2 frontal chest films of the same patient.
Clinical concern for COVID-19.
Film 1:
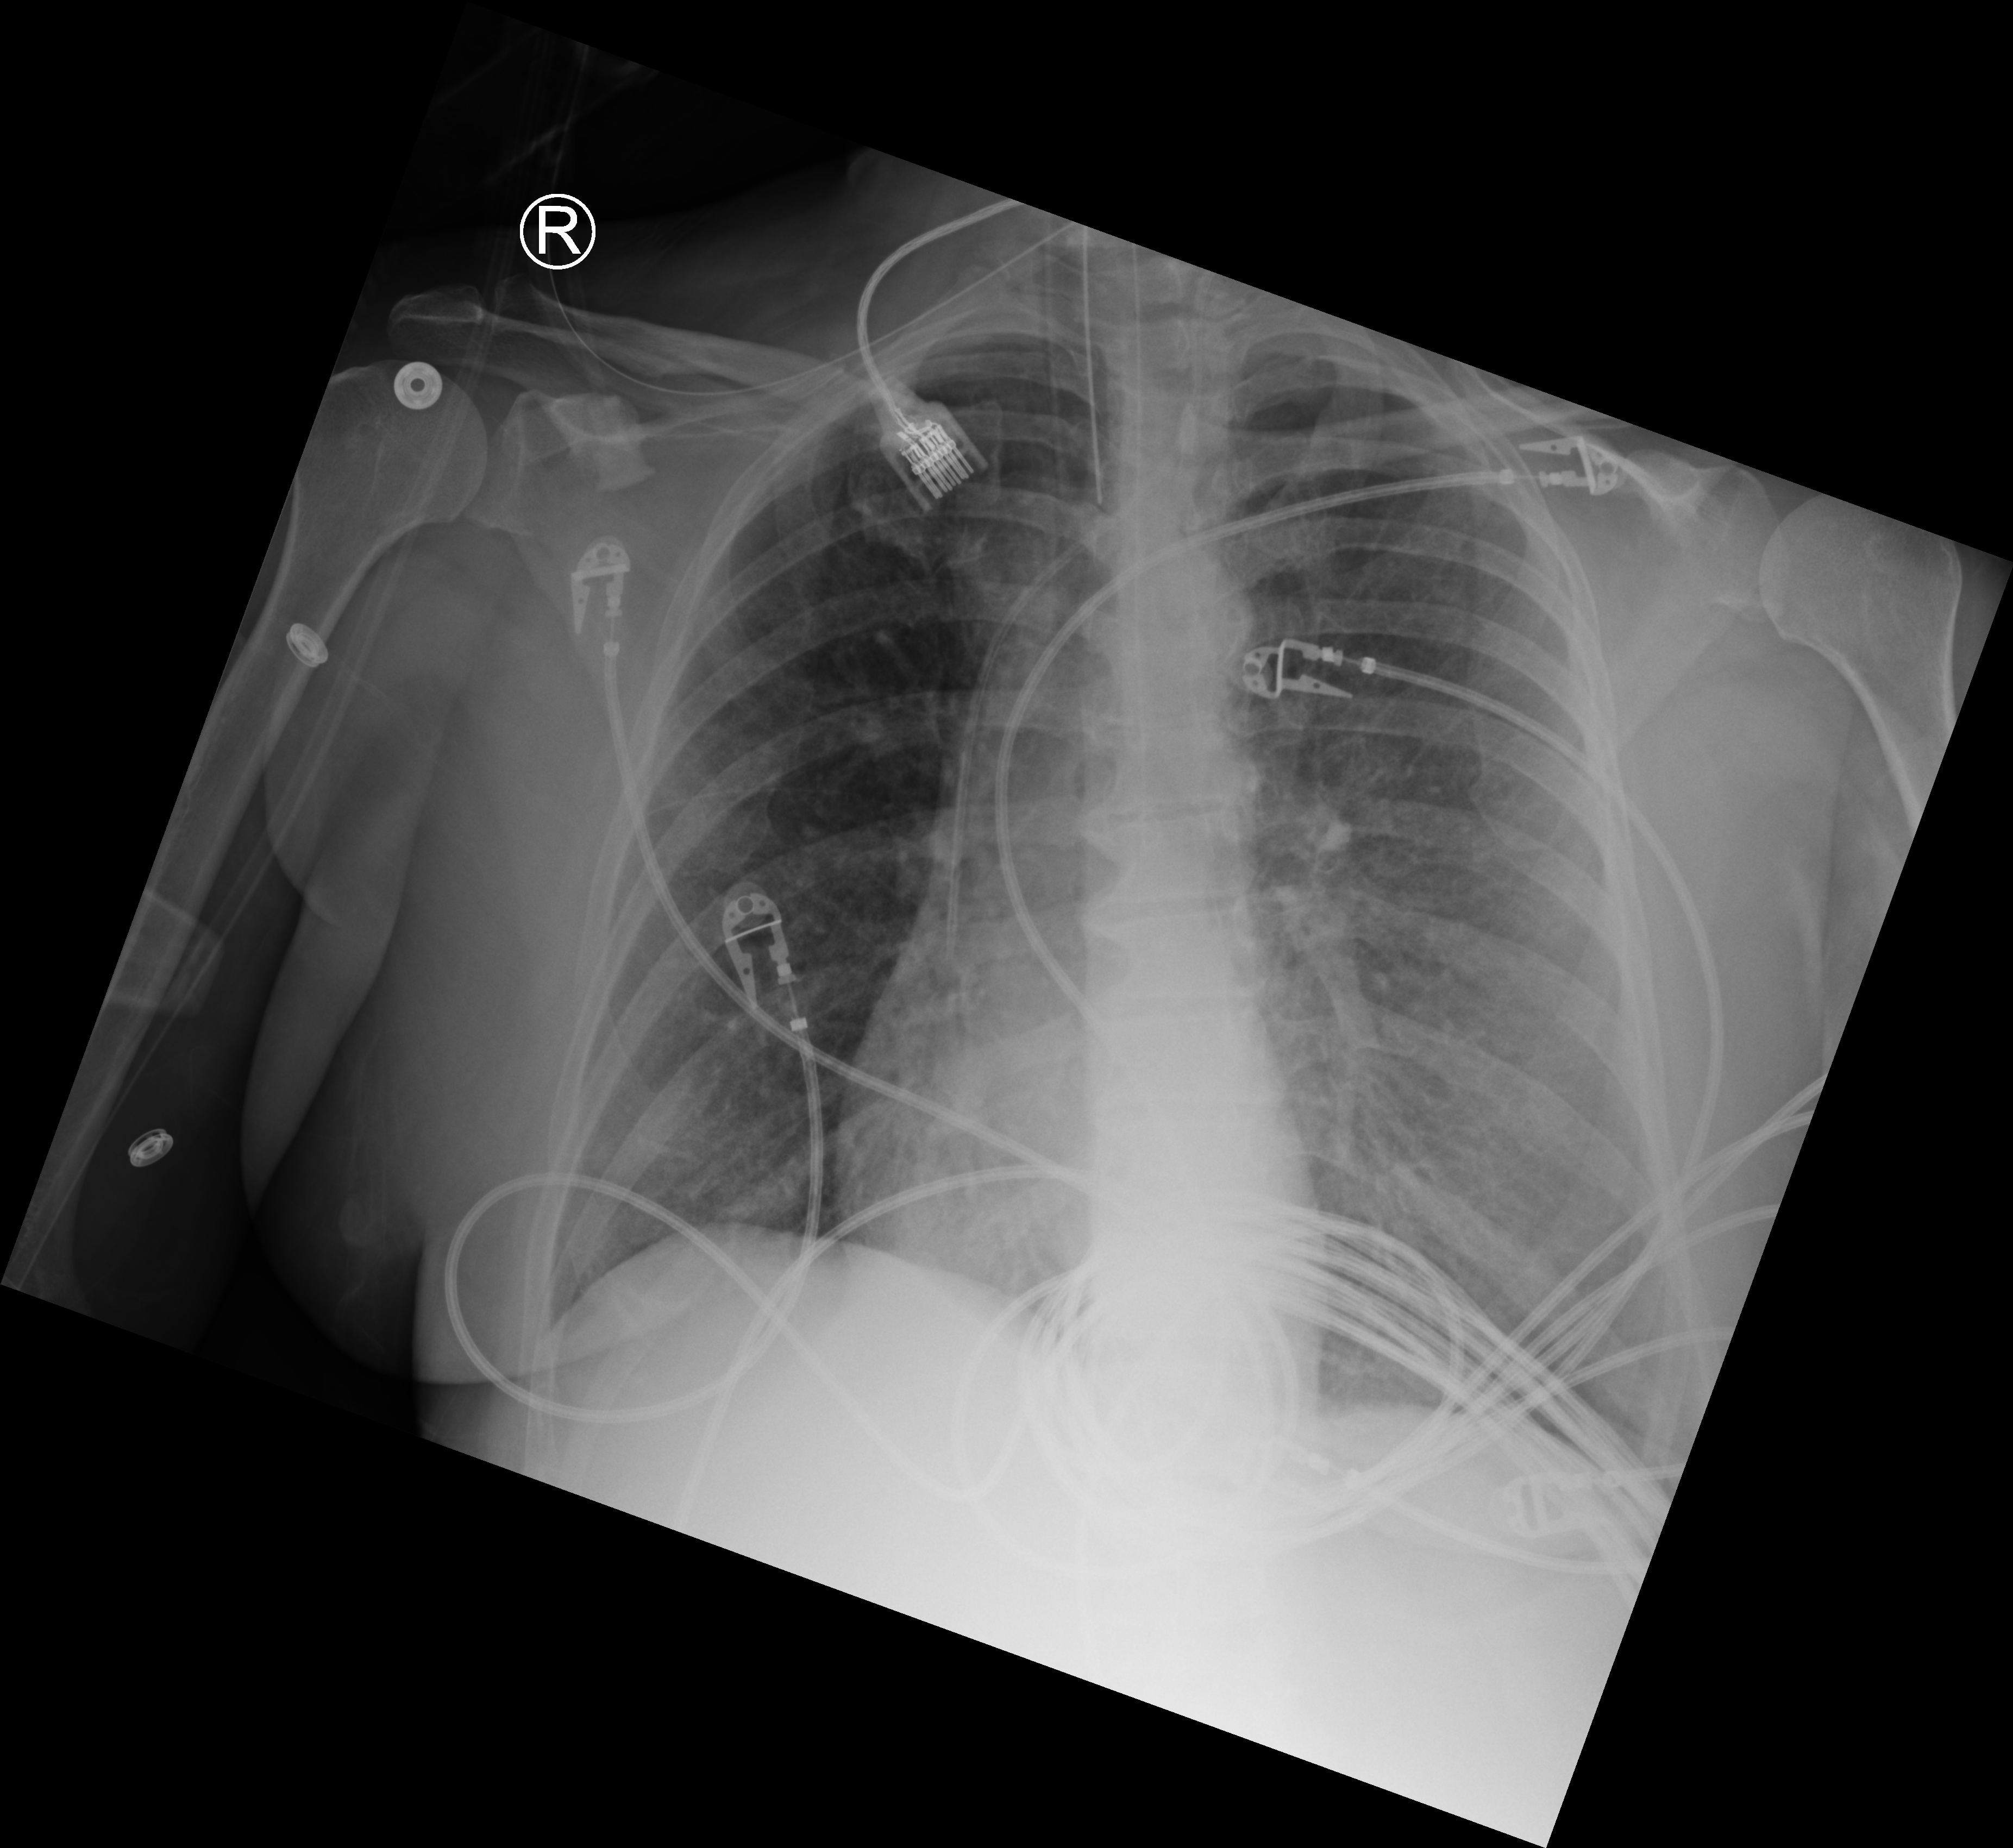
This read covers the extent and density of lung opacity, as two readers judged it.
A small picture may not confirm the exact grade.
Right lung: ground-glass opacity, involving 25–50%. Left lung: ground-glass opacity, involving 25–75% (readers differ).
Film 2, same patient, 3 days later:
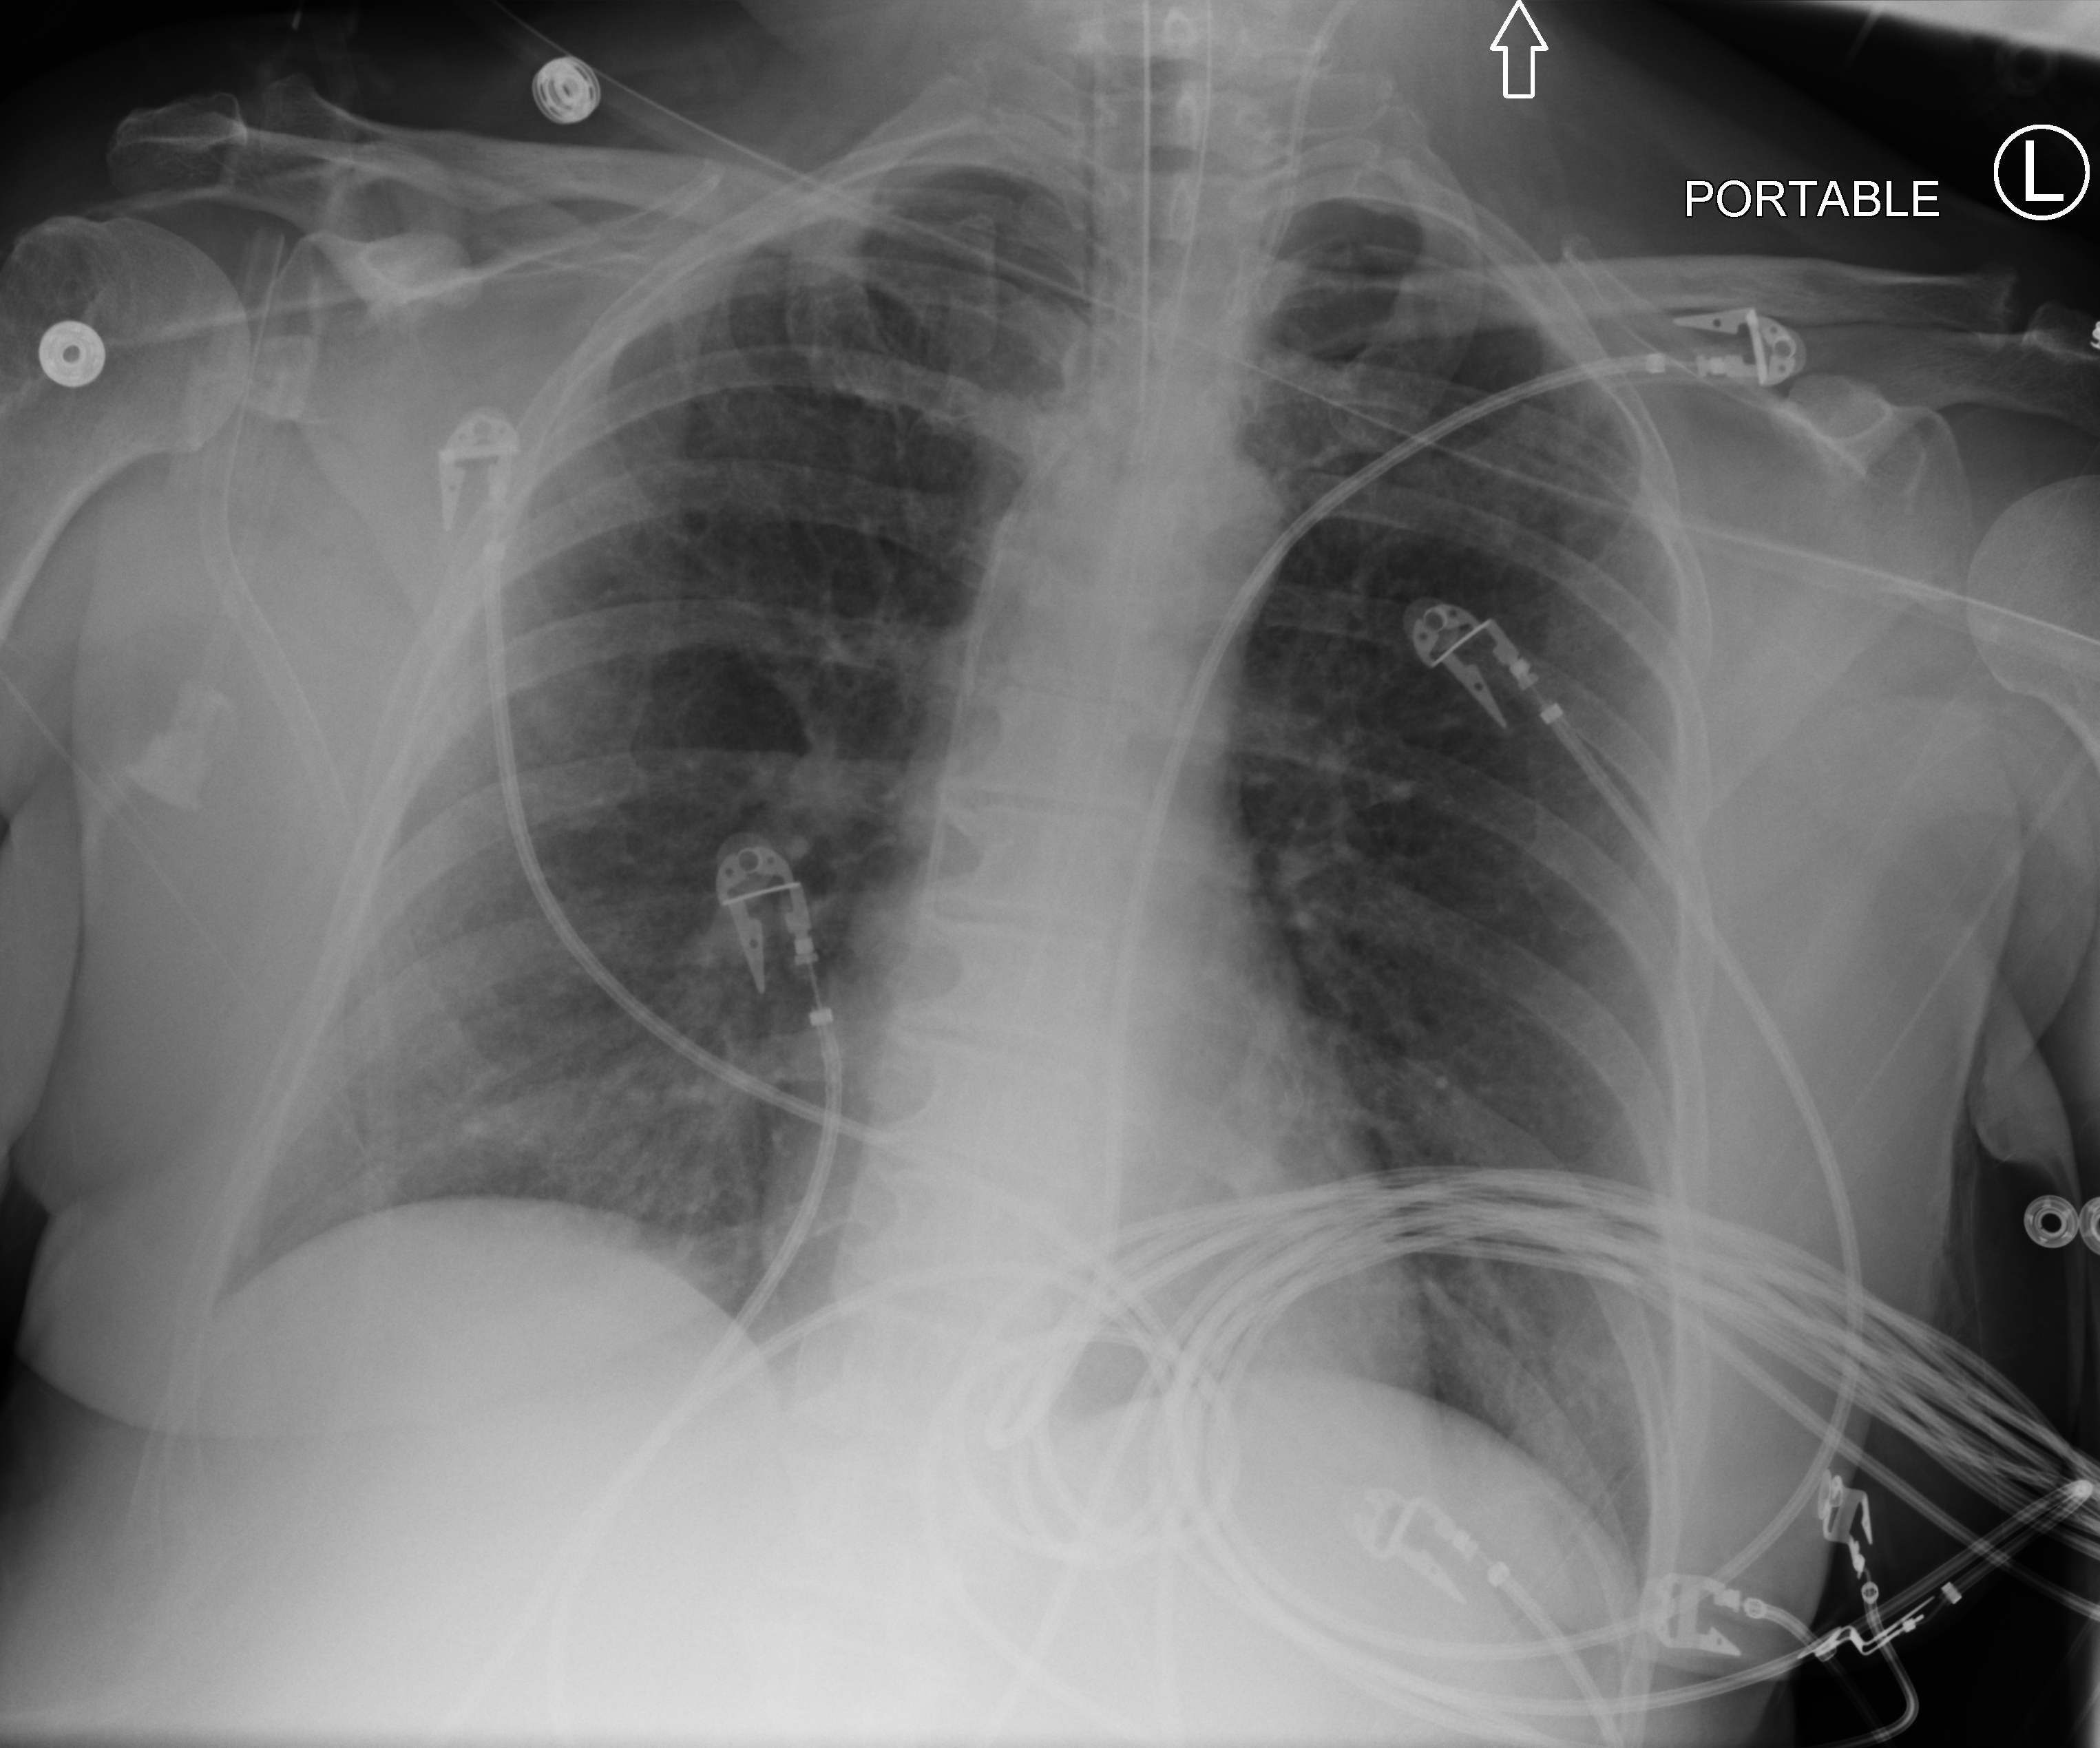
Right lung: ground-glass opacity, involving under 25%. Left lung: ground-glass opacity, involving under 25%.
Mean total extent fell from 4.5 of 8 on the first film to 2 on the last.